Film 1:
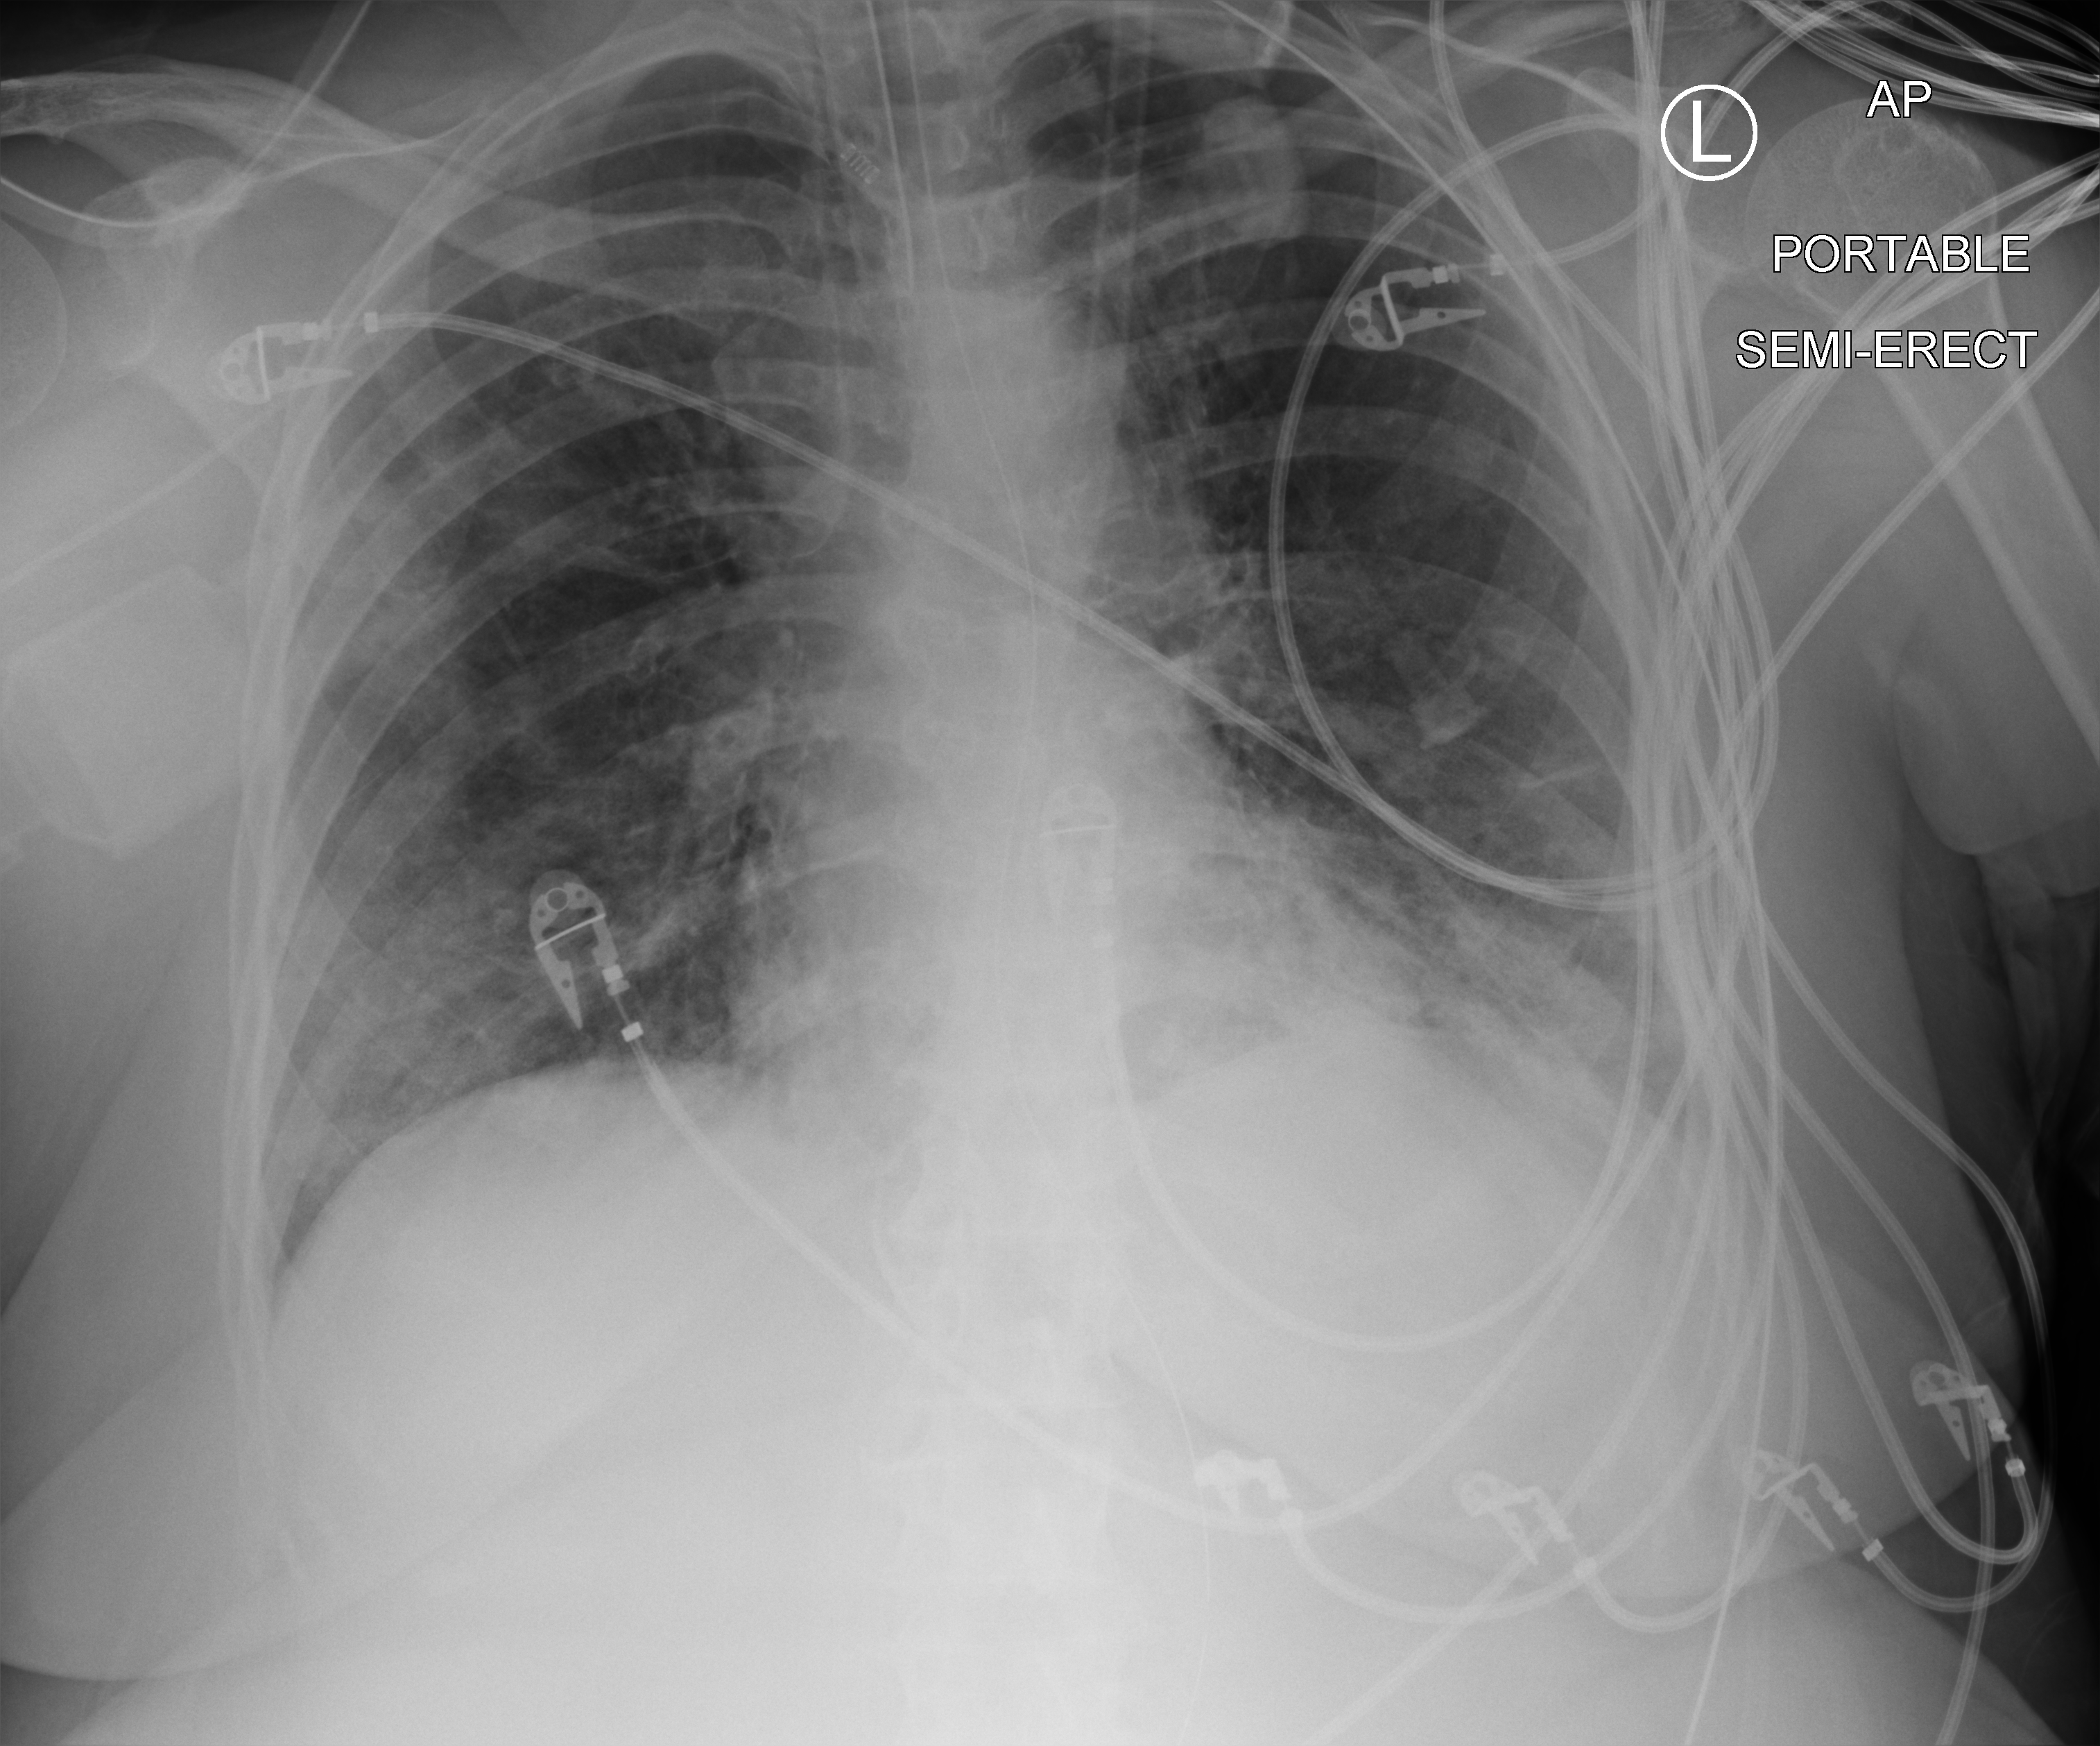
Frontal chest radiograph.
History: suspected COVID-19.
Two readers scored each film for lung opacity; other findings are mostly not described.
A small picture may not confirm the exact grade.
Right lung: one reader saw mixed opacity, mostly consolidation, involving 51–75%; the other saw mixed opacity, mostly ground-glass, involving 51–75%. Left lung: one reader saw mixed opacity, mostly consolidation, involving 25–50%; the other saw mixed opacity, mostly ground-glass, involving 51–75%.
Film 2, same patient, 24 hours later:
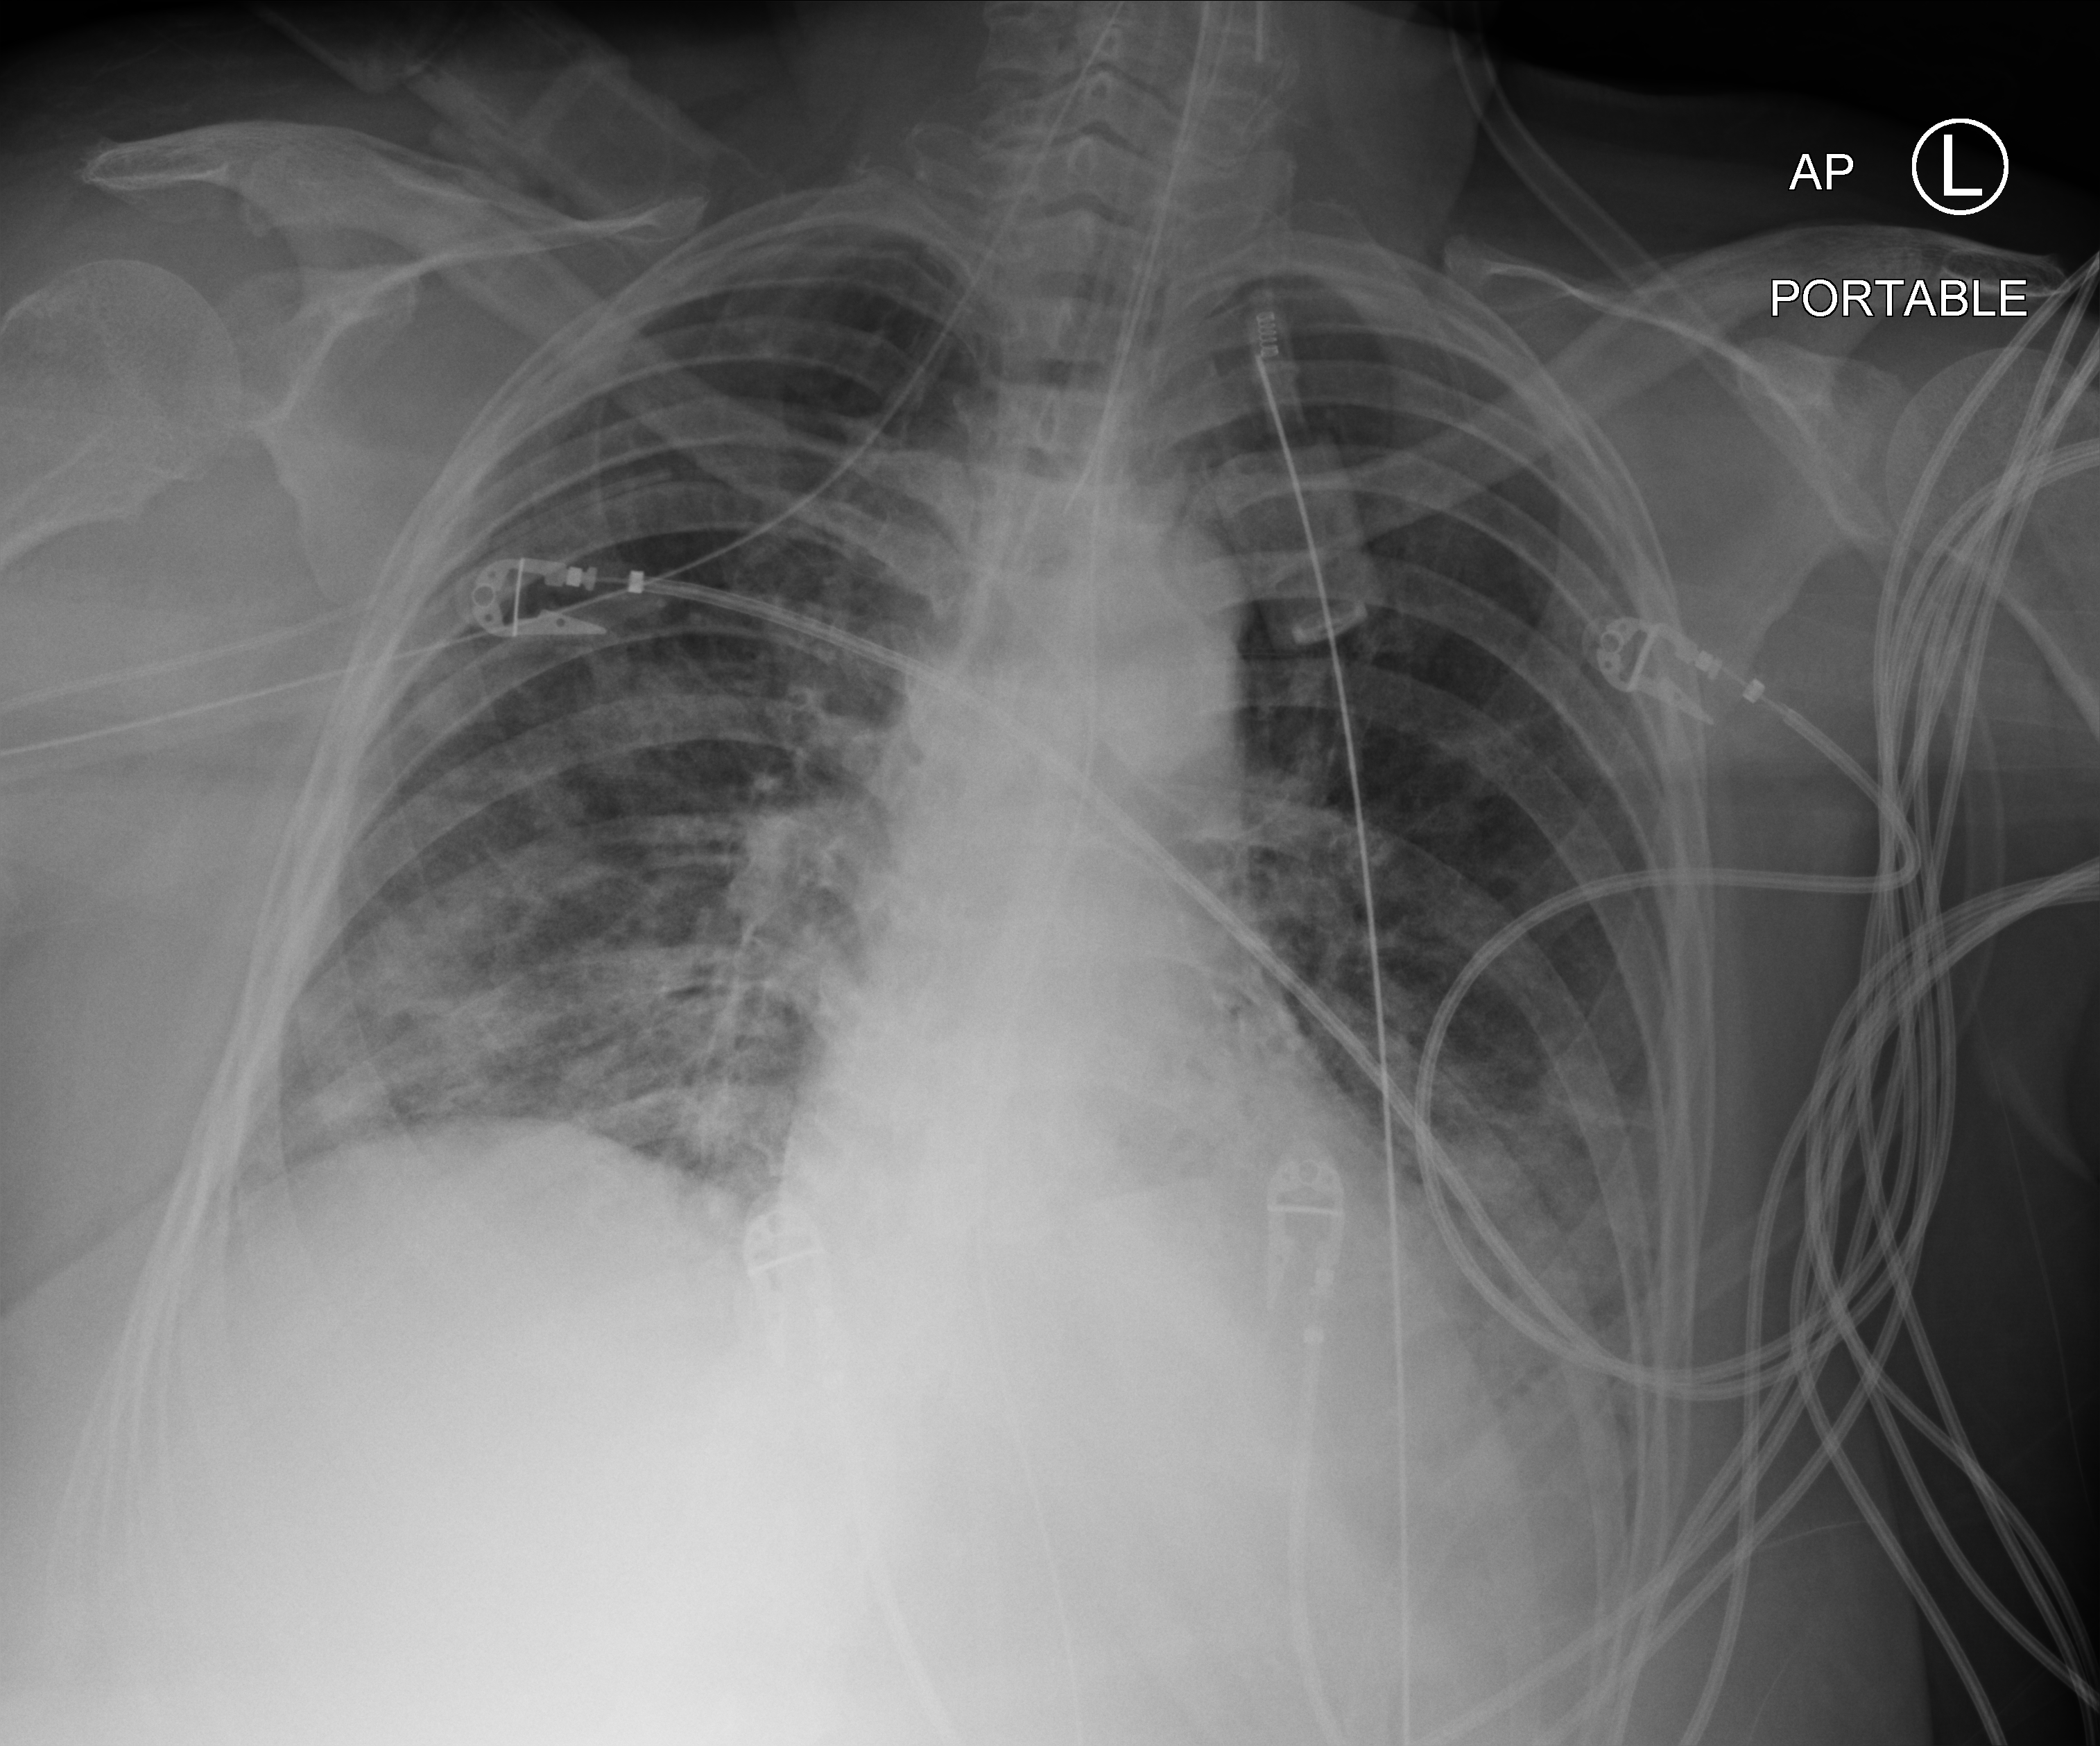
Right lung: one reader saw mixed opacity, mostly consolidation, involving 51–75%; the other saw mixed opacity, mostly ground-glass, involving 51–75%. Left lung: one reader saw mixed opacity, mostly consolidation, involving 25–50%; the other saw mixed opacity, mostly ground-glass, involving 25–50%.
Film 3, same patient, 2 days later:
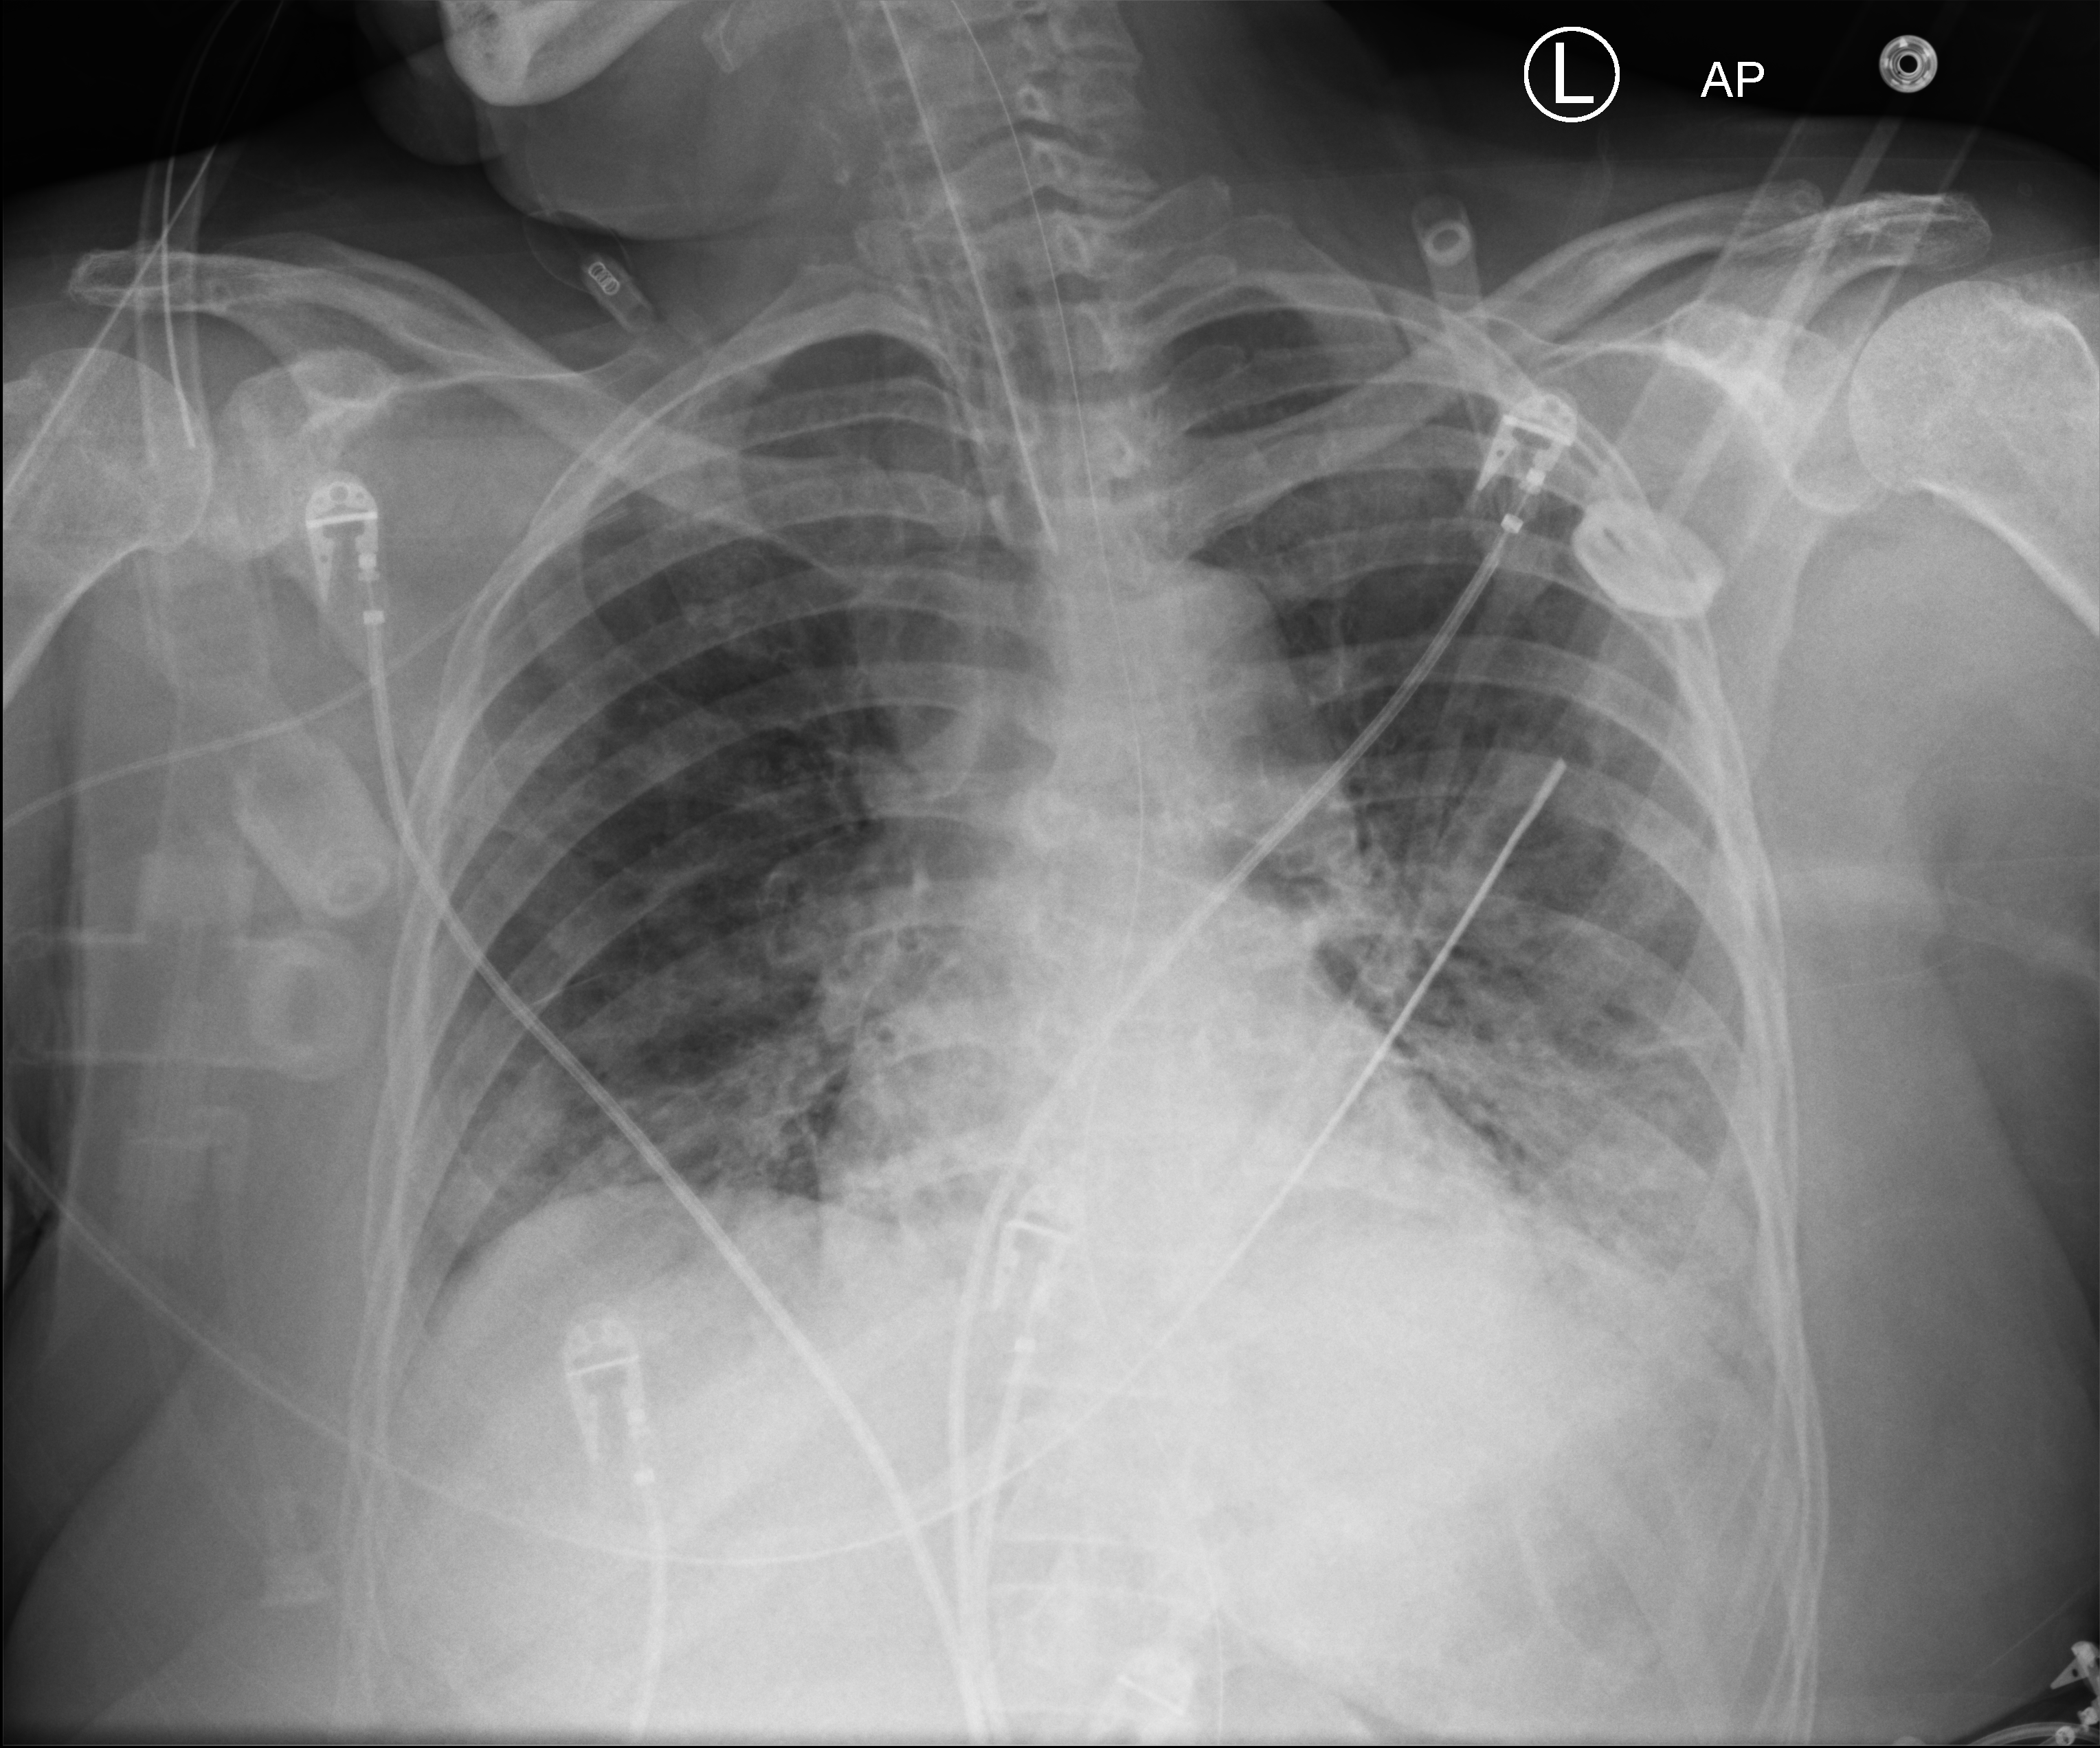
Right lung: one reader saw mixed opacity, mostly consolidation, involving 25–50%; the other saw mixed opacity, mostly ground-glass, involving 51–75%. Left lung: mixed opacity, mostly consolidation, involving 25–50%.
Mean total extent fell from 5.5 of 8 on the first film to 4.5 on the last.